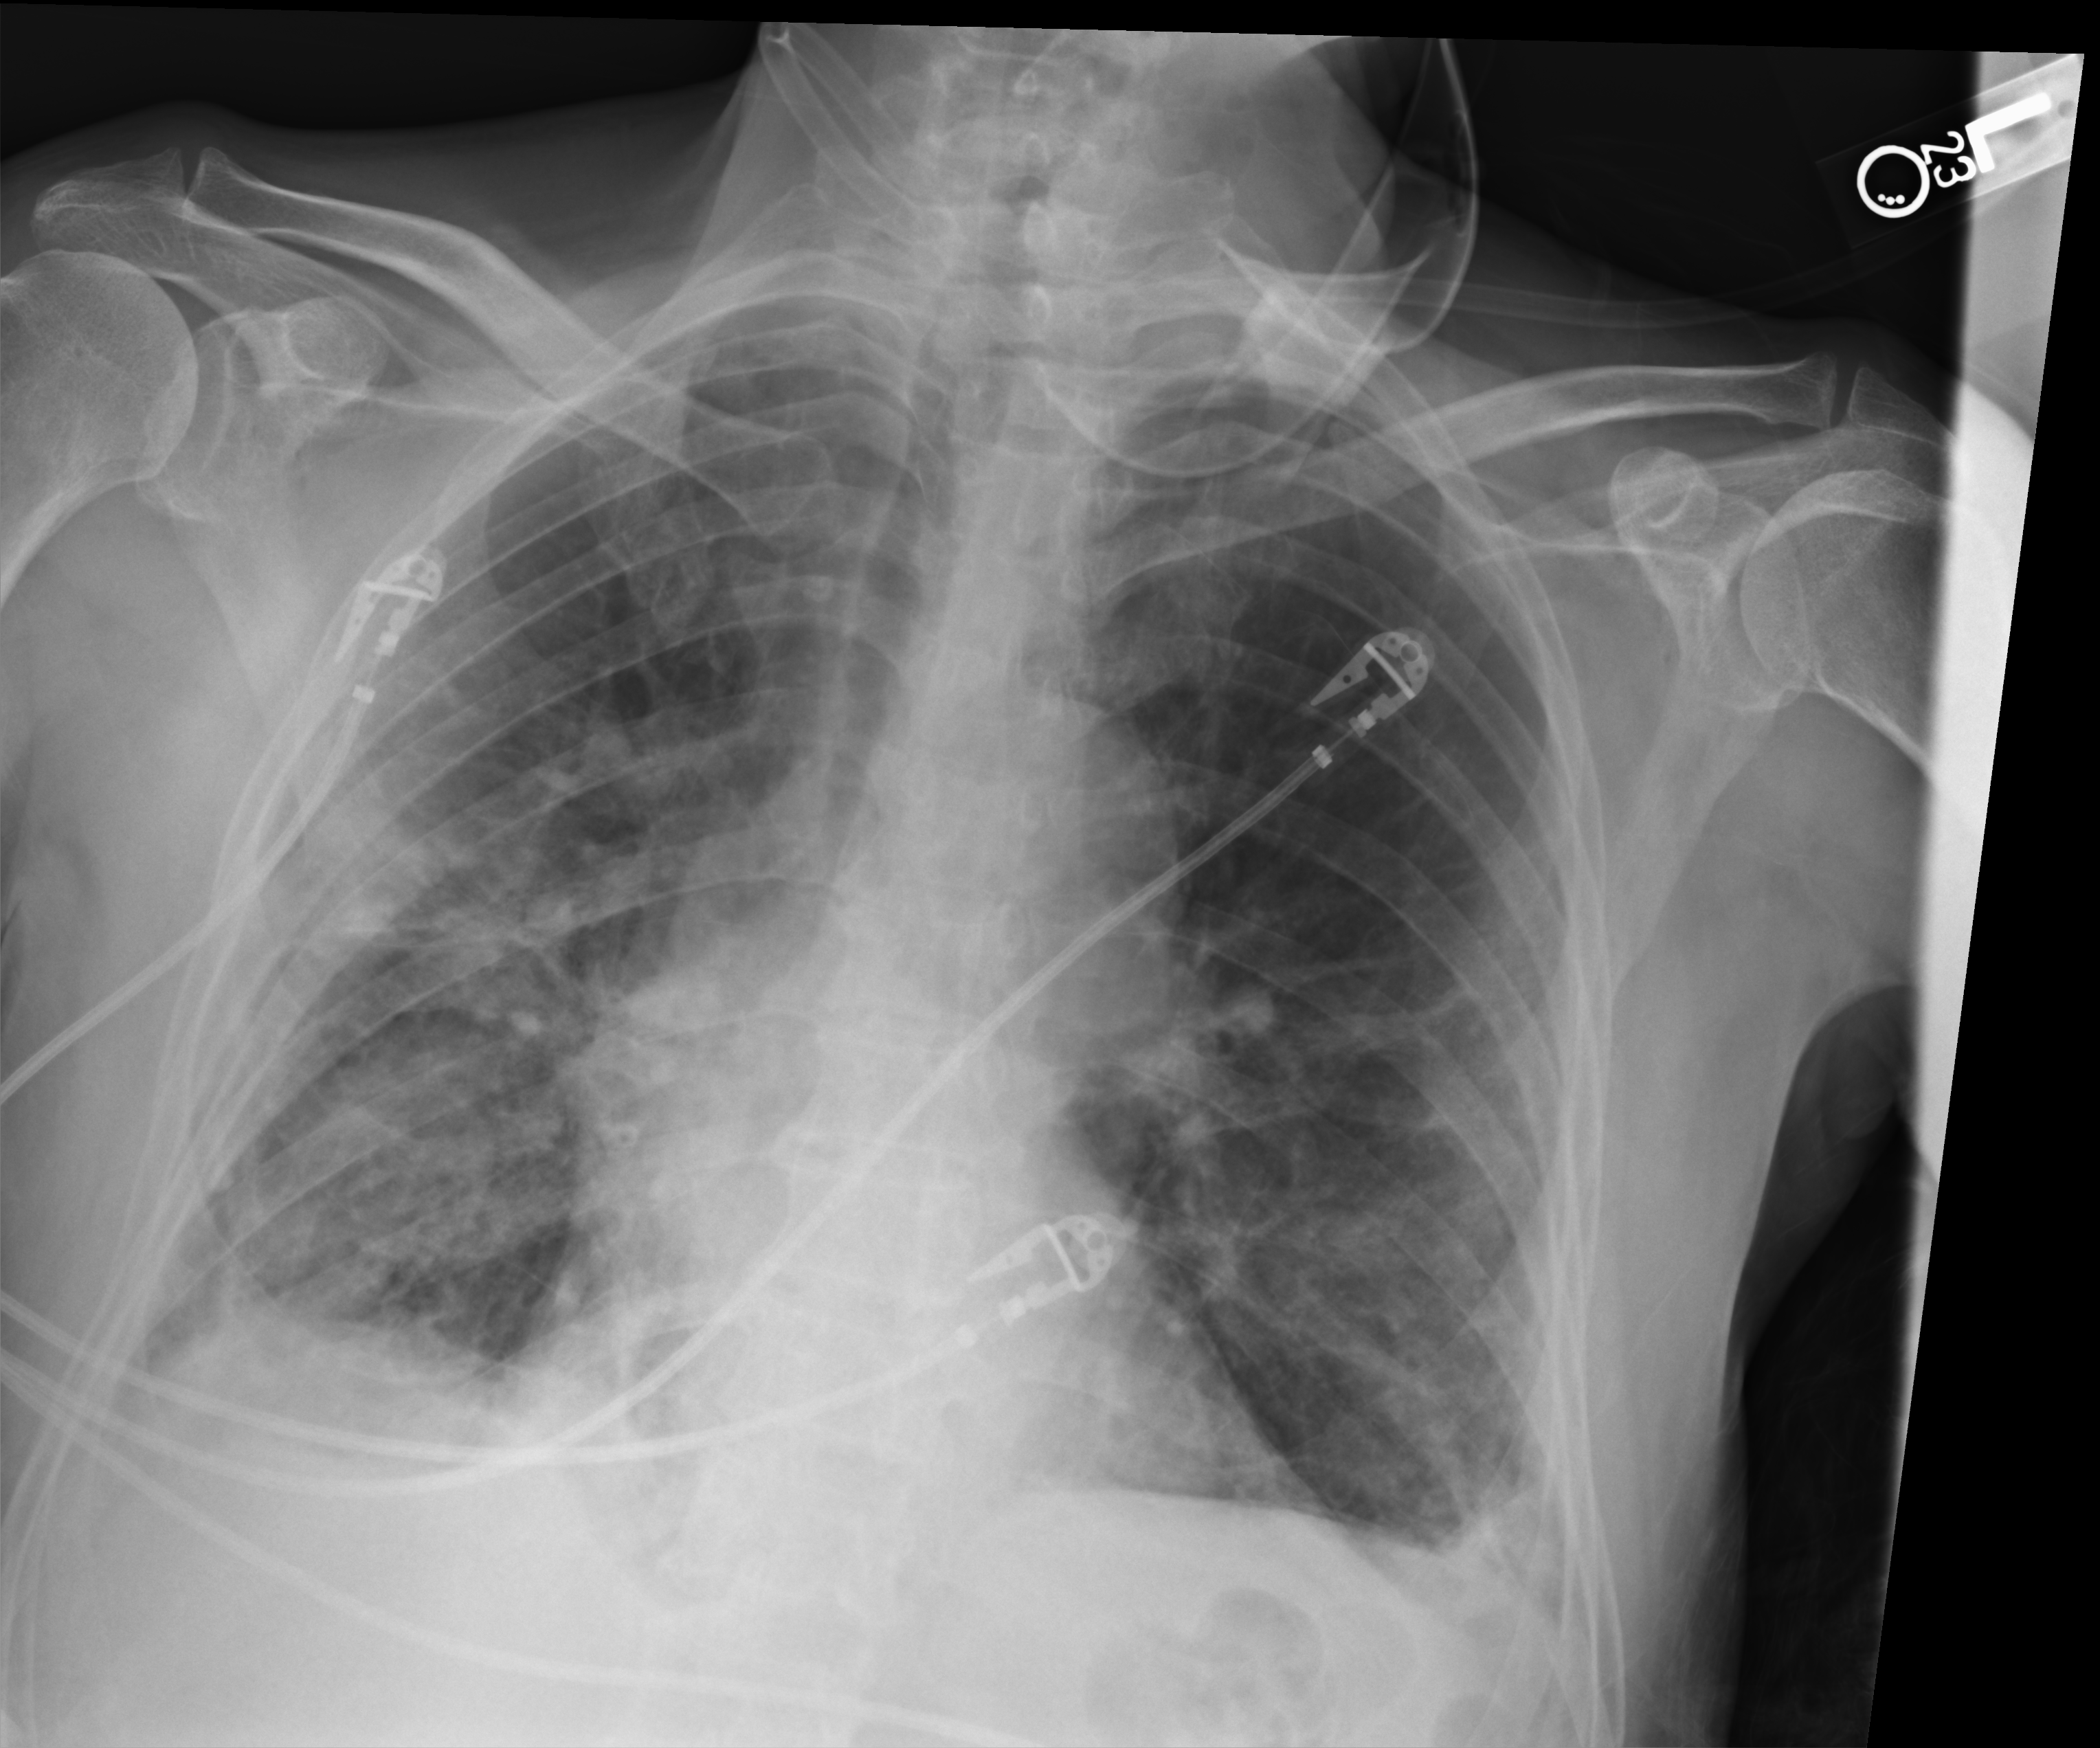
Frontal chest radiograph.
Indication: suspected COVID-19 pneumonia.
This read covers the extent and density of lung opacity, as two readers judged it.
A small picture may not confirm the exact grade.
Right lung: one reader saw ground-glass opacity, involving 25–50%; the other saw mixed opacity, mostly ground-glass, involving 51–75%. Left lung: one reader saw ground-glass opacity, involving under 25%; the other saw mixed opacity, mostly ground-glass, involving 25–50%.